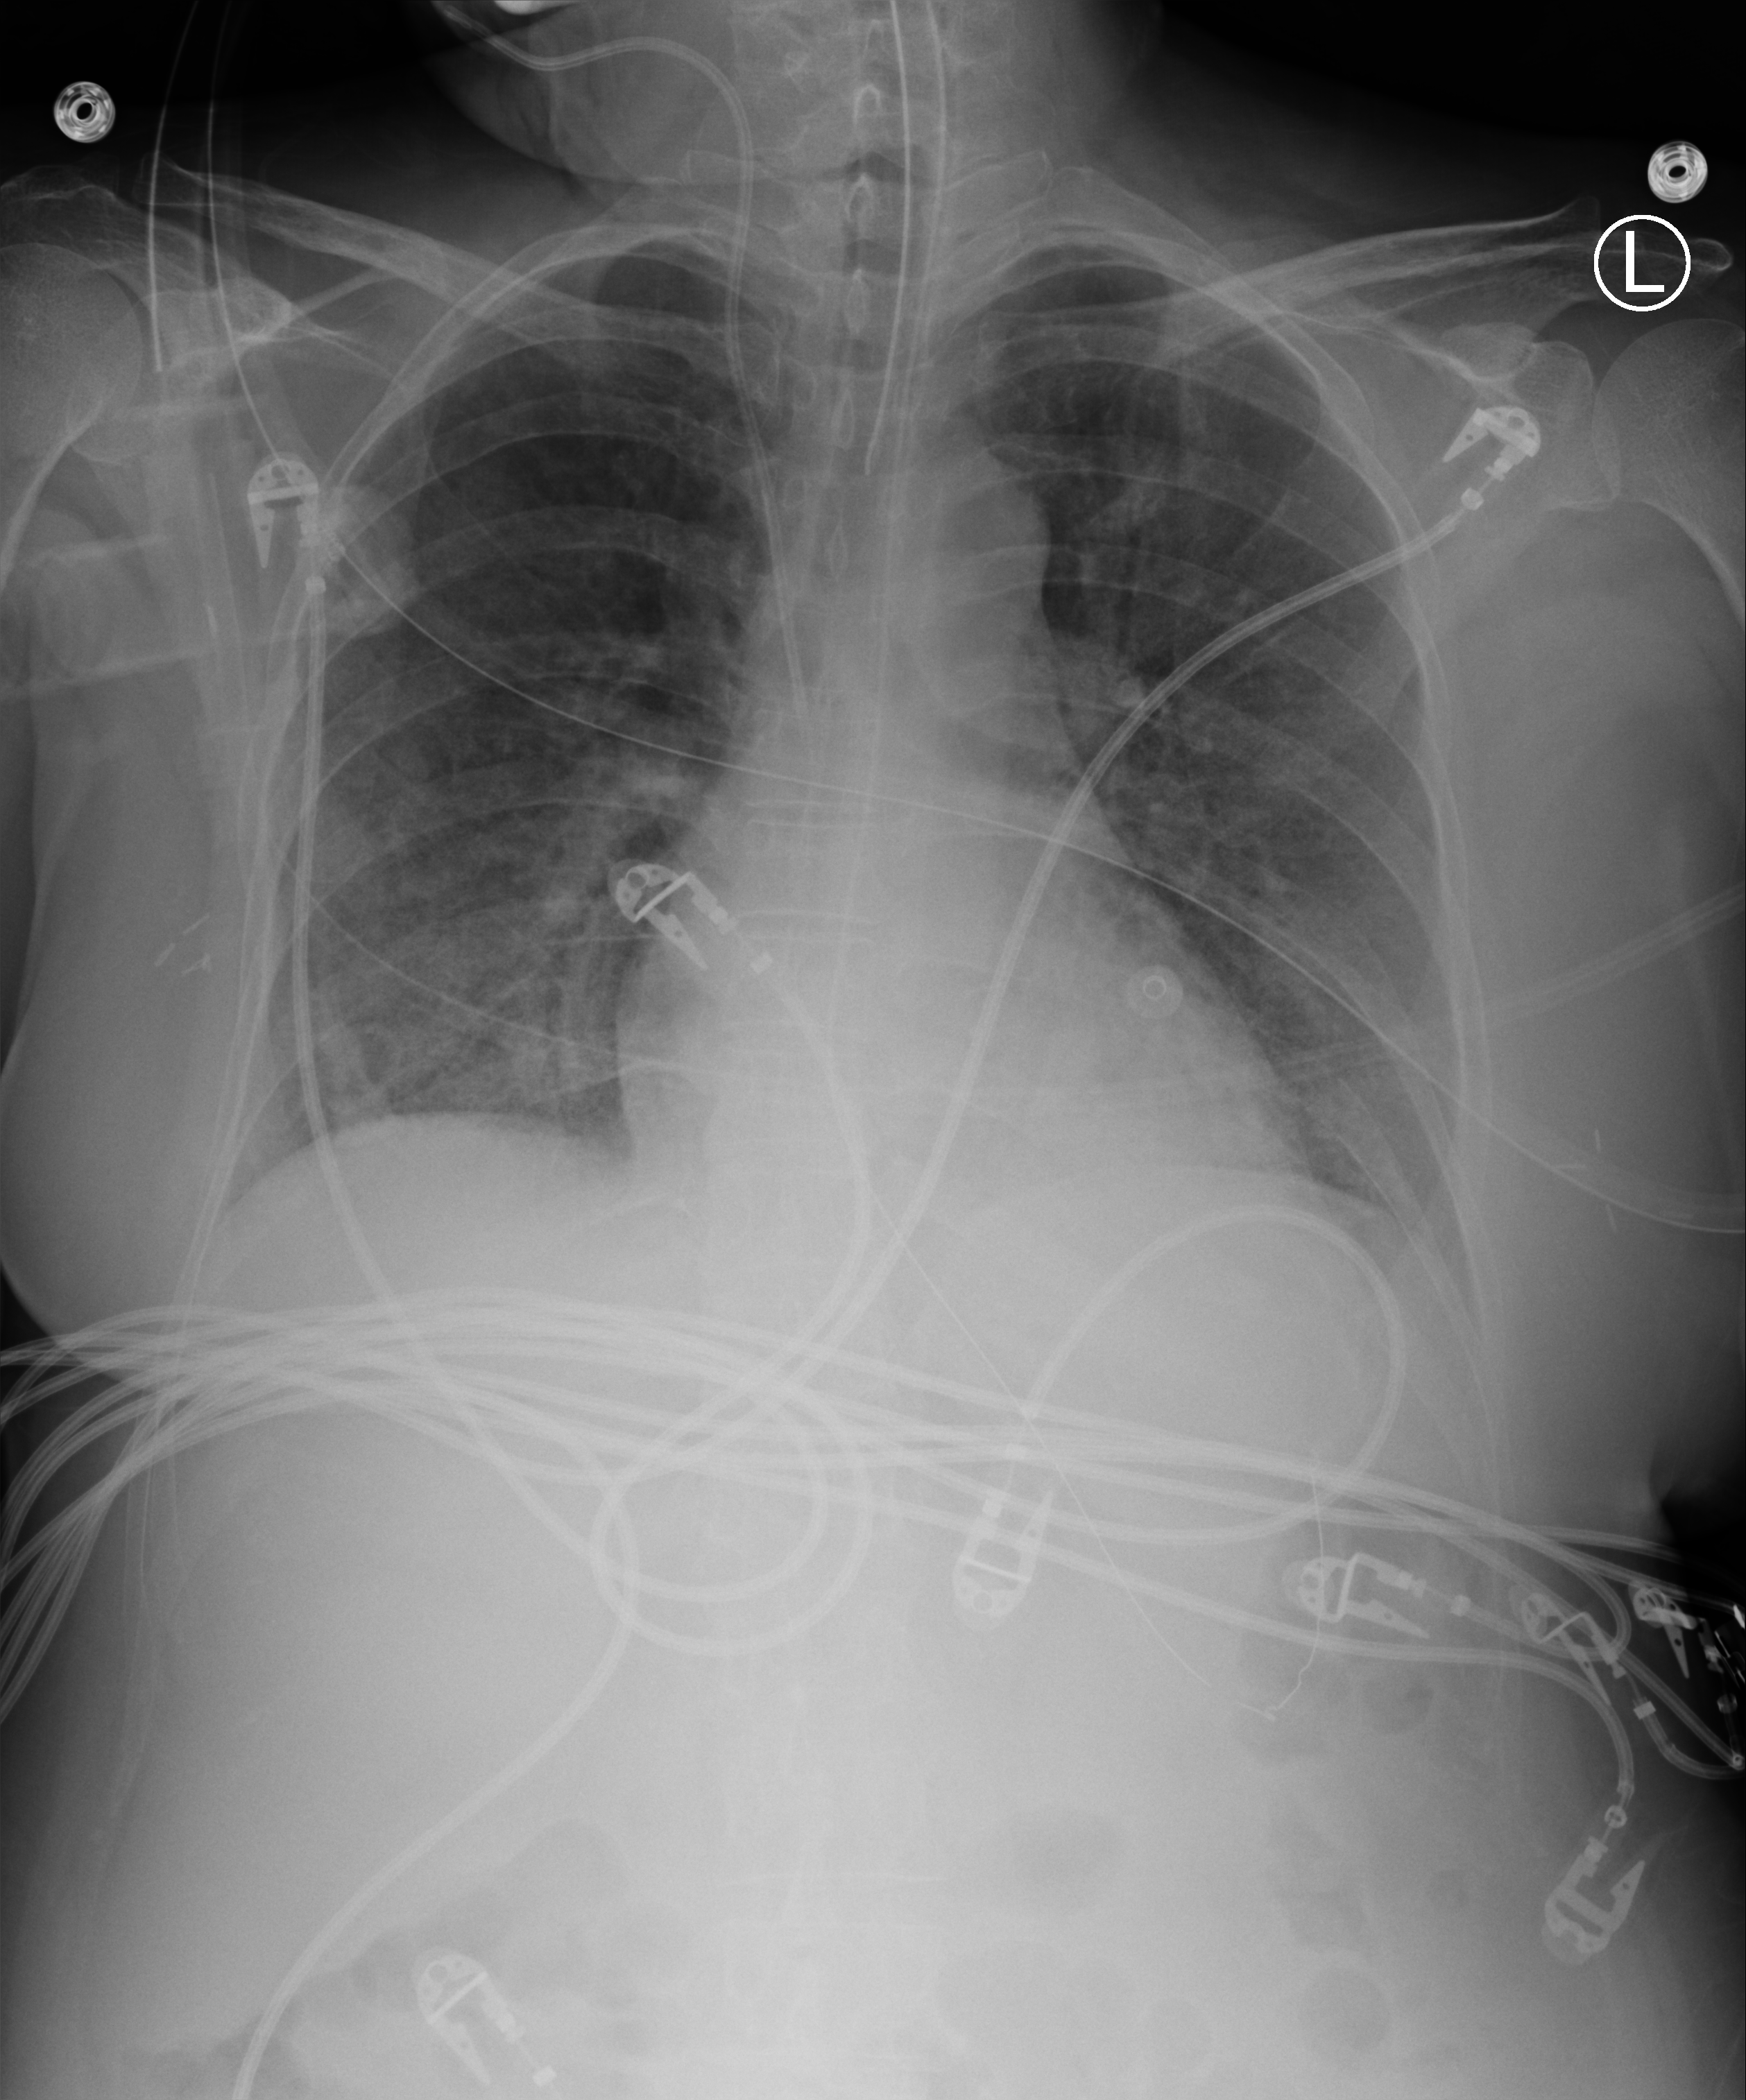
Frontal chest radiograph.
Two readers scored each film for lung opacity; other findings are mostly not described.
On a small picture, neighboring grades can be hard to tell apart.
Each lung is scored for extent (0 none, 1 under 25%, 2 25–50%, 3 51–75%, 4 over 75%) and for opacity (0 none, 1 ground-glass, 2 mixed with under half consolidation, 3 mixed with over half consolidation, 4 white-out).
{"reads": [{"right_extent": 3, "right_opacity": 1, "left_extent": 3, "left_opacity": 1}, {"right_extent": 2, "right_opacity": 1, "left_extent": 2, "left_opacity": 1}]}